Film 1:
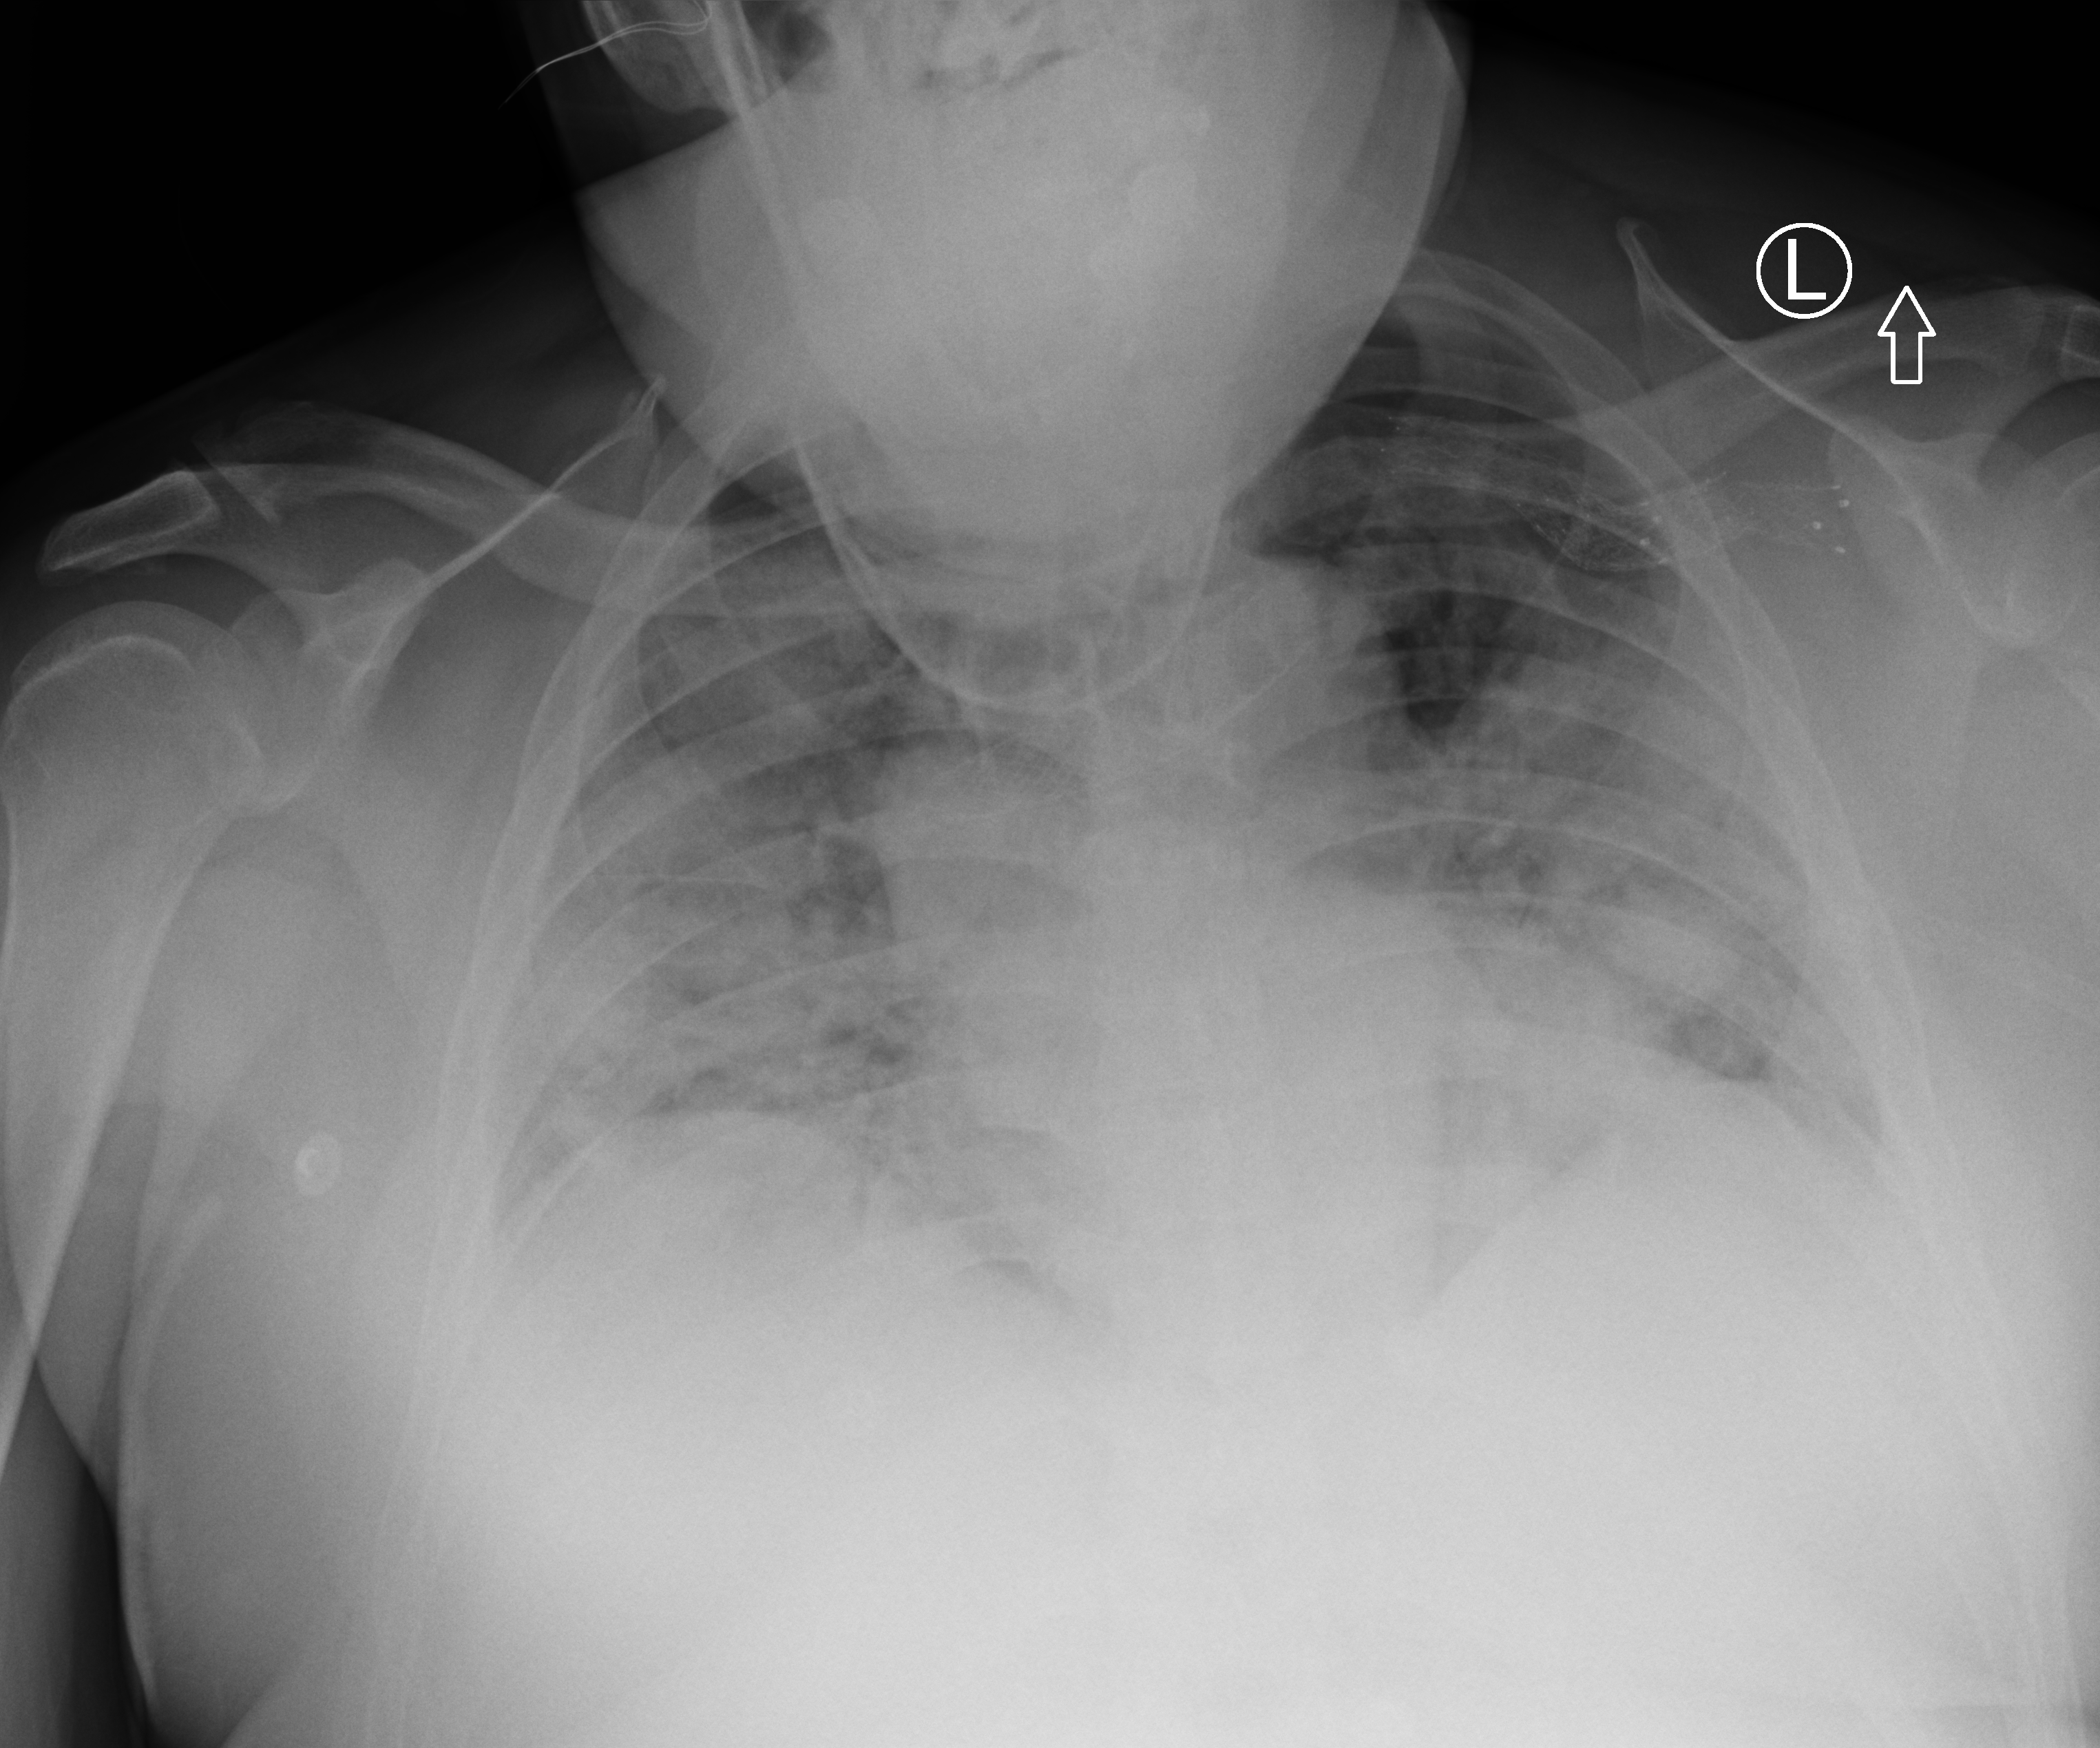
Frontal chest film.
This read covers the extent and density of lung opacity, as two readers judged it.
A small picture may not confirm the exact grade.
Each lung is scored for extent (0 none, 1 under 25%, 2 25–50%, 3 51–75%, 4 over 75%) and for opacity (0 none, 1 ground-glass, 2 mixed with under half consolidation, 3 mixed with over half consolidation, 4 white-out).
{"reads": [{"right_extent": 4, "right_opacity": 3, "left_extent": 3, "left_opacity": 2}, {"right_extent": 4, "right_opacity": 3, "left_extent": 3, "left_opacity": 3}]}
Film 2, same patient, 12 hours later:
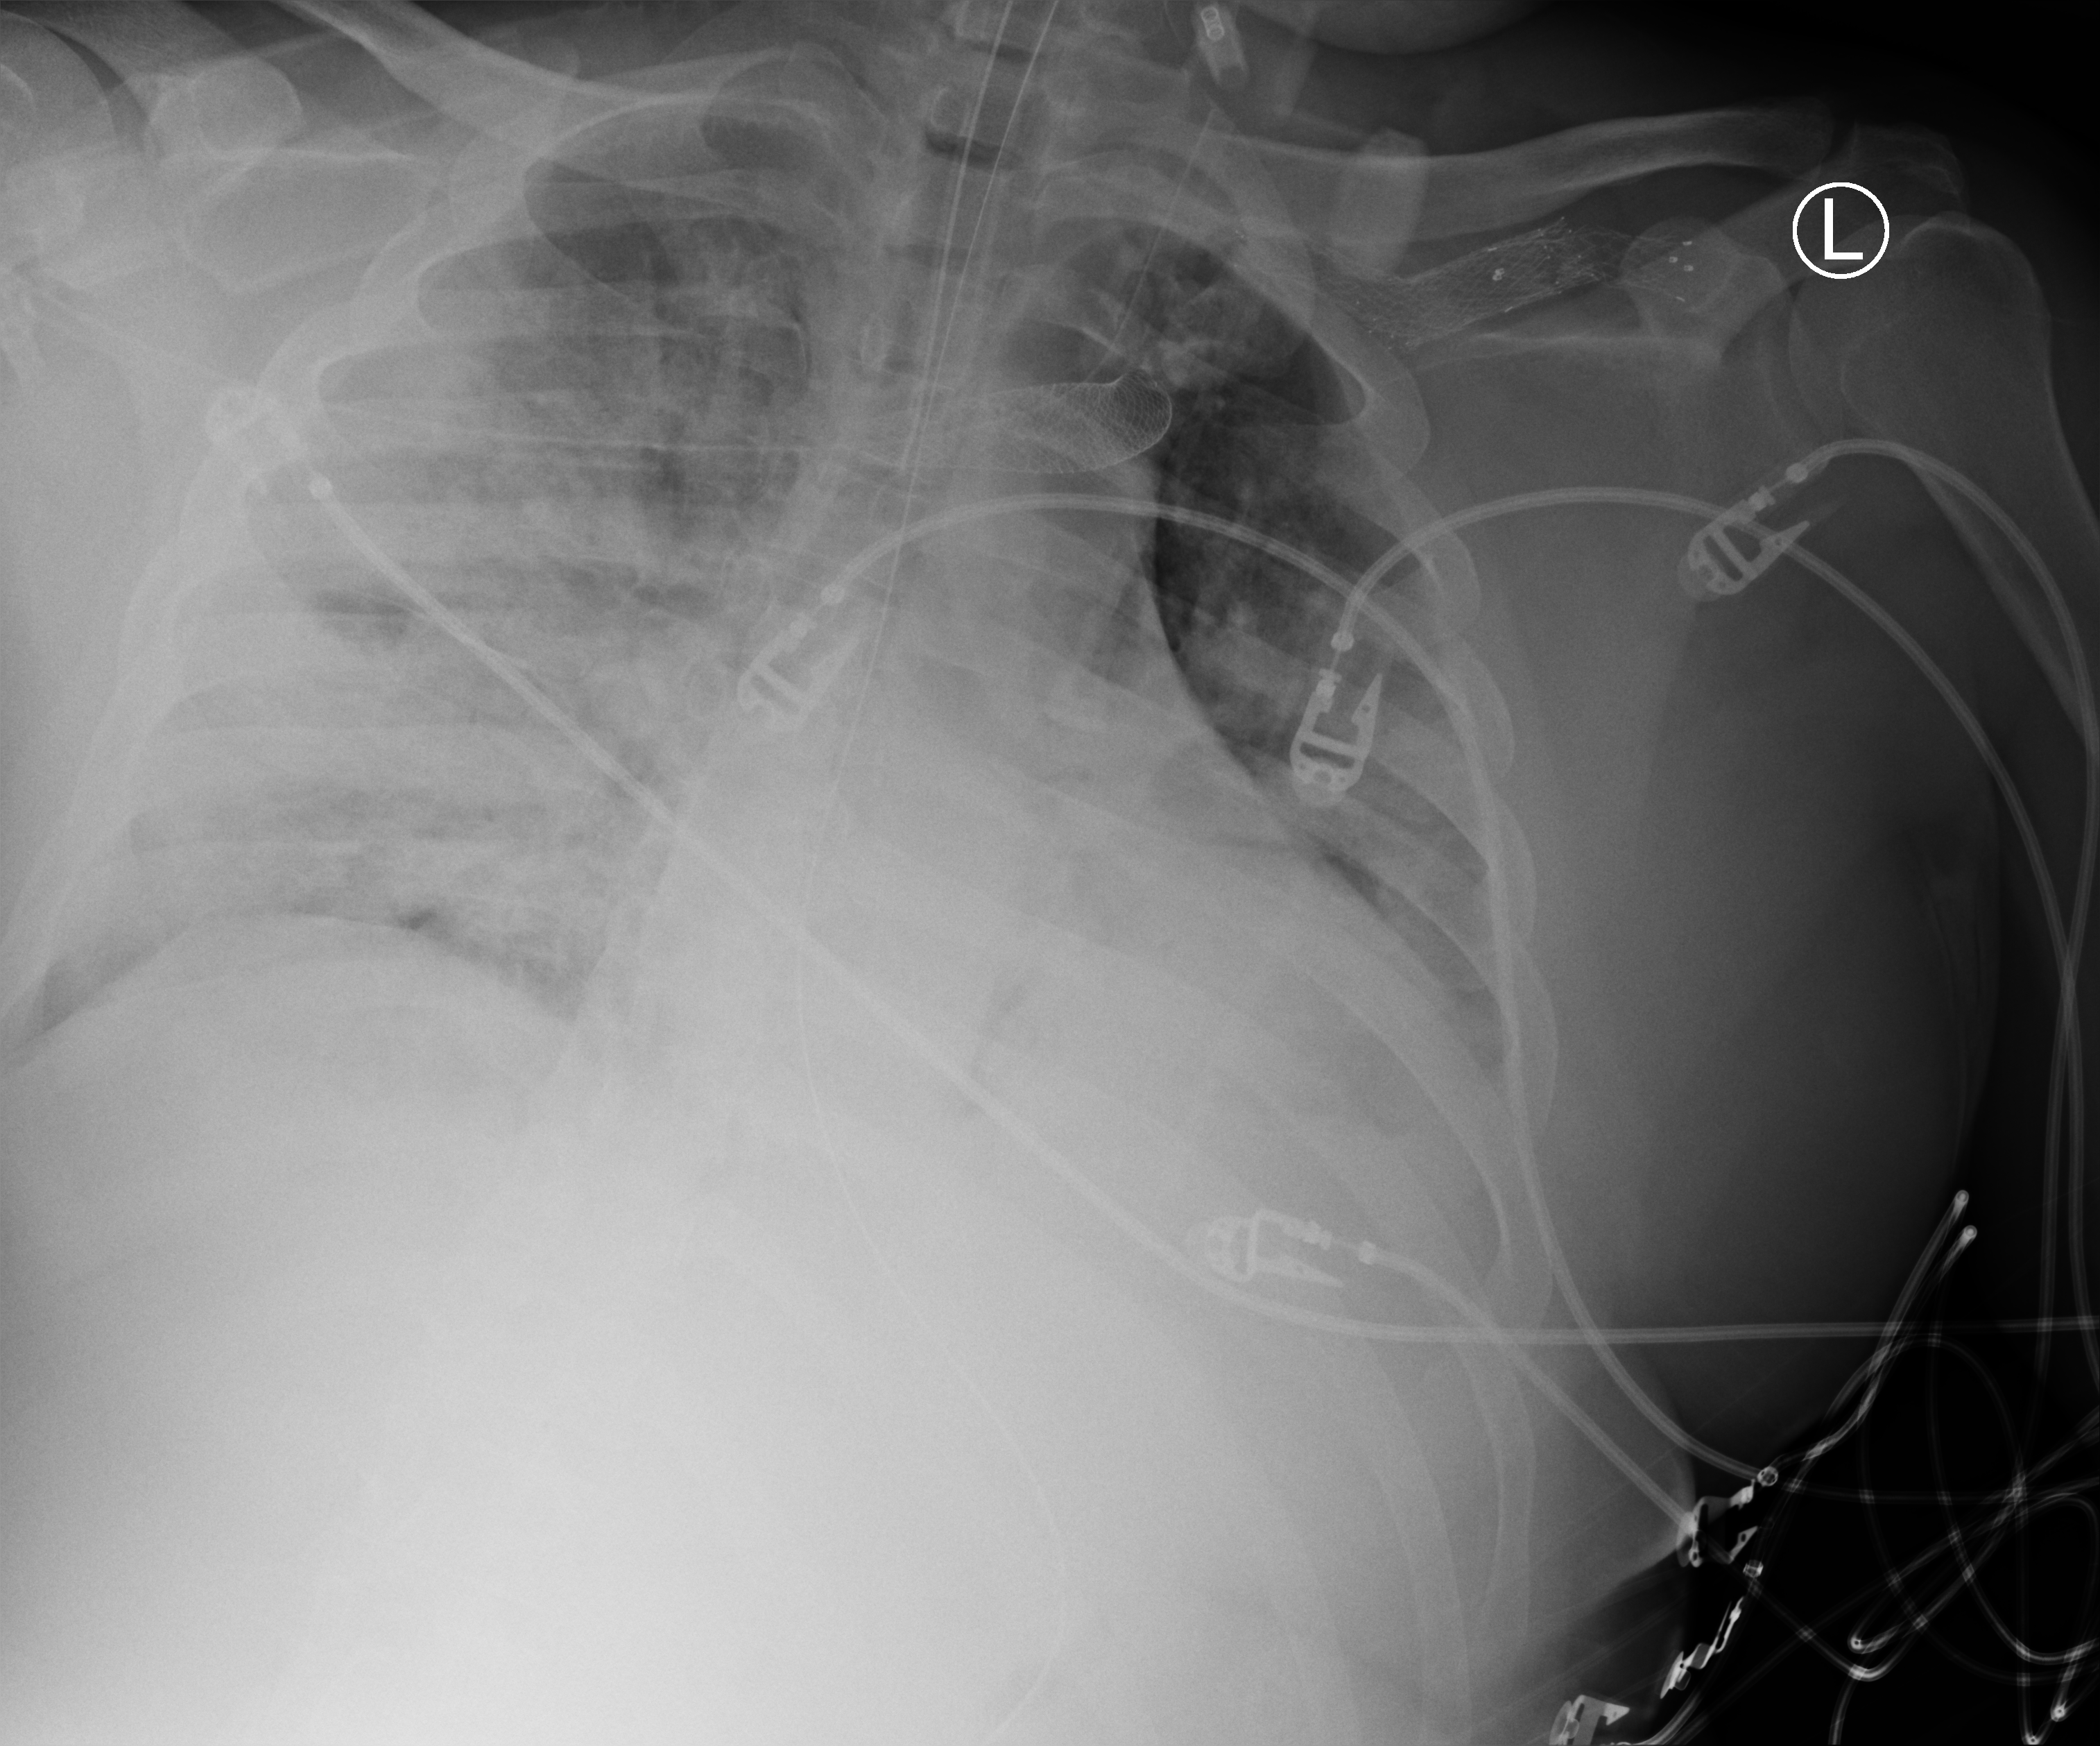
{"reads": [{"right_extent": 4, "right_opacity": 3, "left_extent": 3, "left_opacity": 2}, {"right_extent": 4, "right_opacity": 3, "left_extent": 3, "left_opacity": 3}]}
The first and last films have the same mean total extent, 7 of 8.